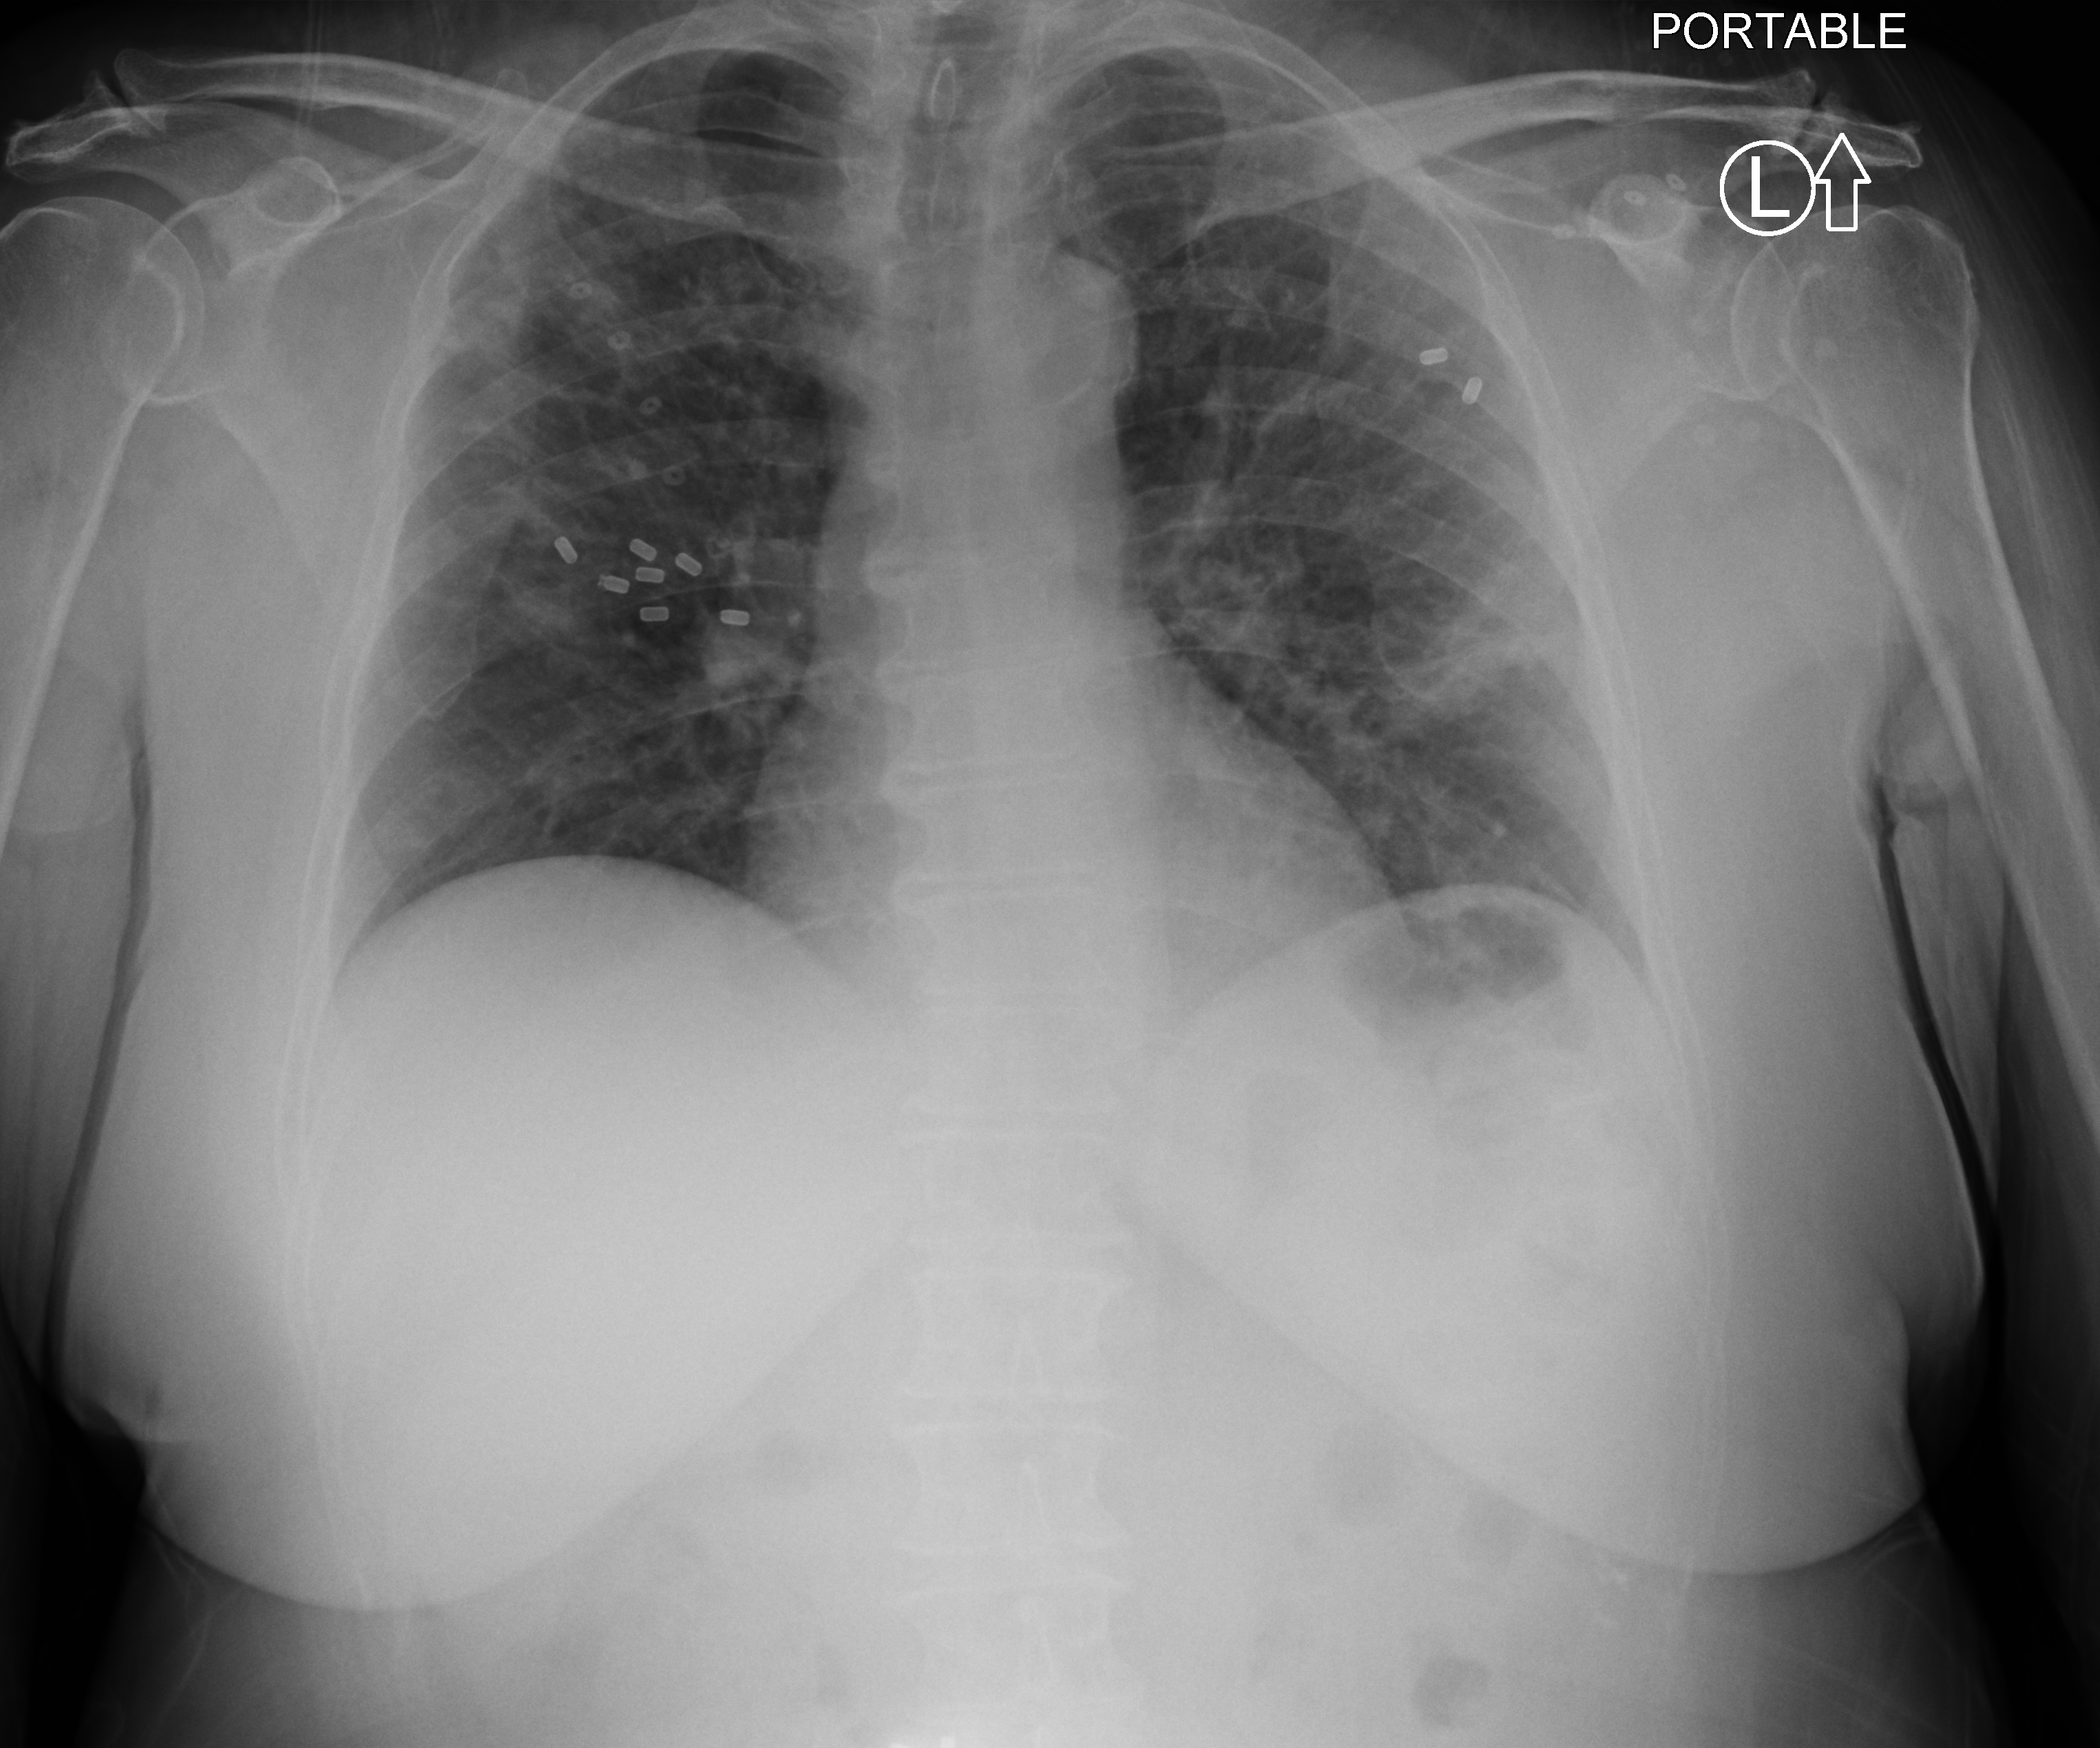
Chest X-ray, frontal view.
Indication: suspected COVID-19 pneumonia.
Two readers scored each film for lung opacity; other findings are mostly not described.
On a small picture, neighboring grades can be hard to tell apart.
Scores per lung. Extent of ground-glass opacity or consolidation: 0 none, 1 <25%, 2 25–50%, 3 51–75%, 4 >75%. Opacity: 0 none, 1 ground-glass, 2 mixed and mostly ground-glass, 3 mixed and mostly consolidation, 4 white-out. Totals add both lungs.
Reader 1: extent right 2, left 3 (total 5); opacity right 1, left 2 (total 3).
Reader 2: extent right 2, left 3 (total 5); opacity right 2, left 2 (total 4).